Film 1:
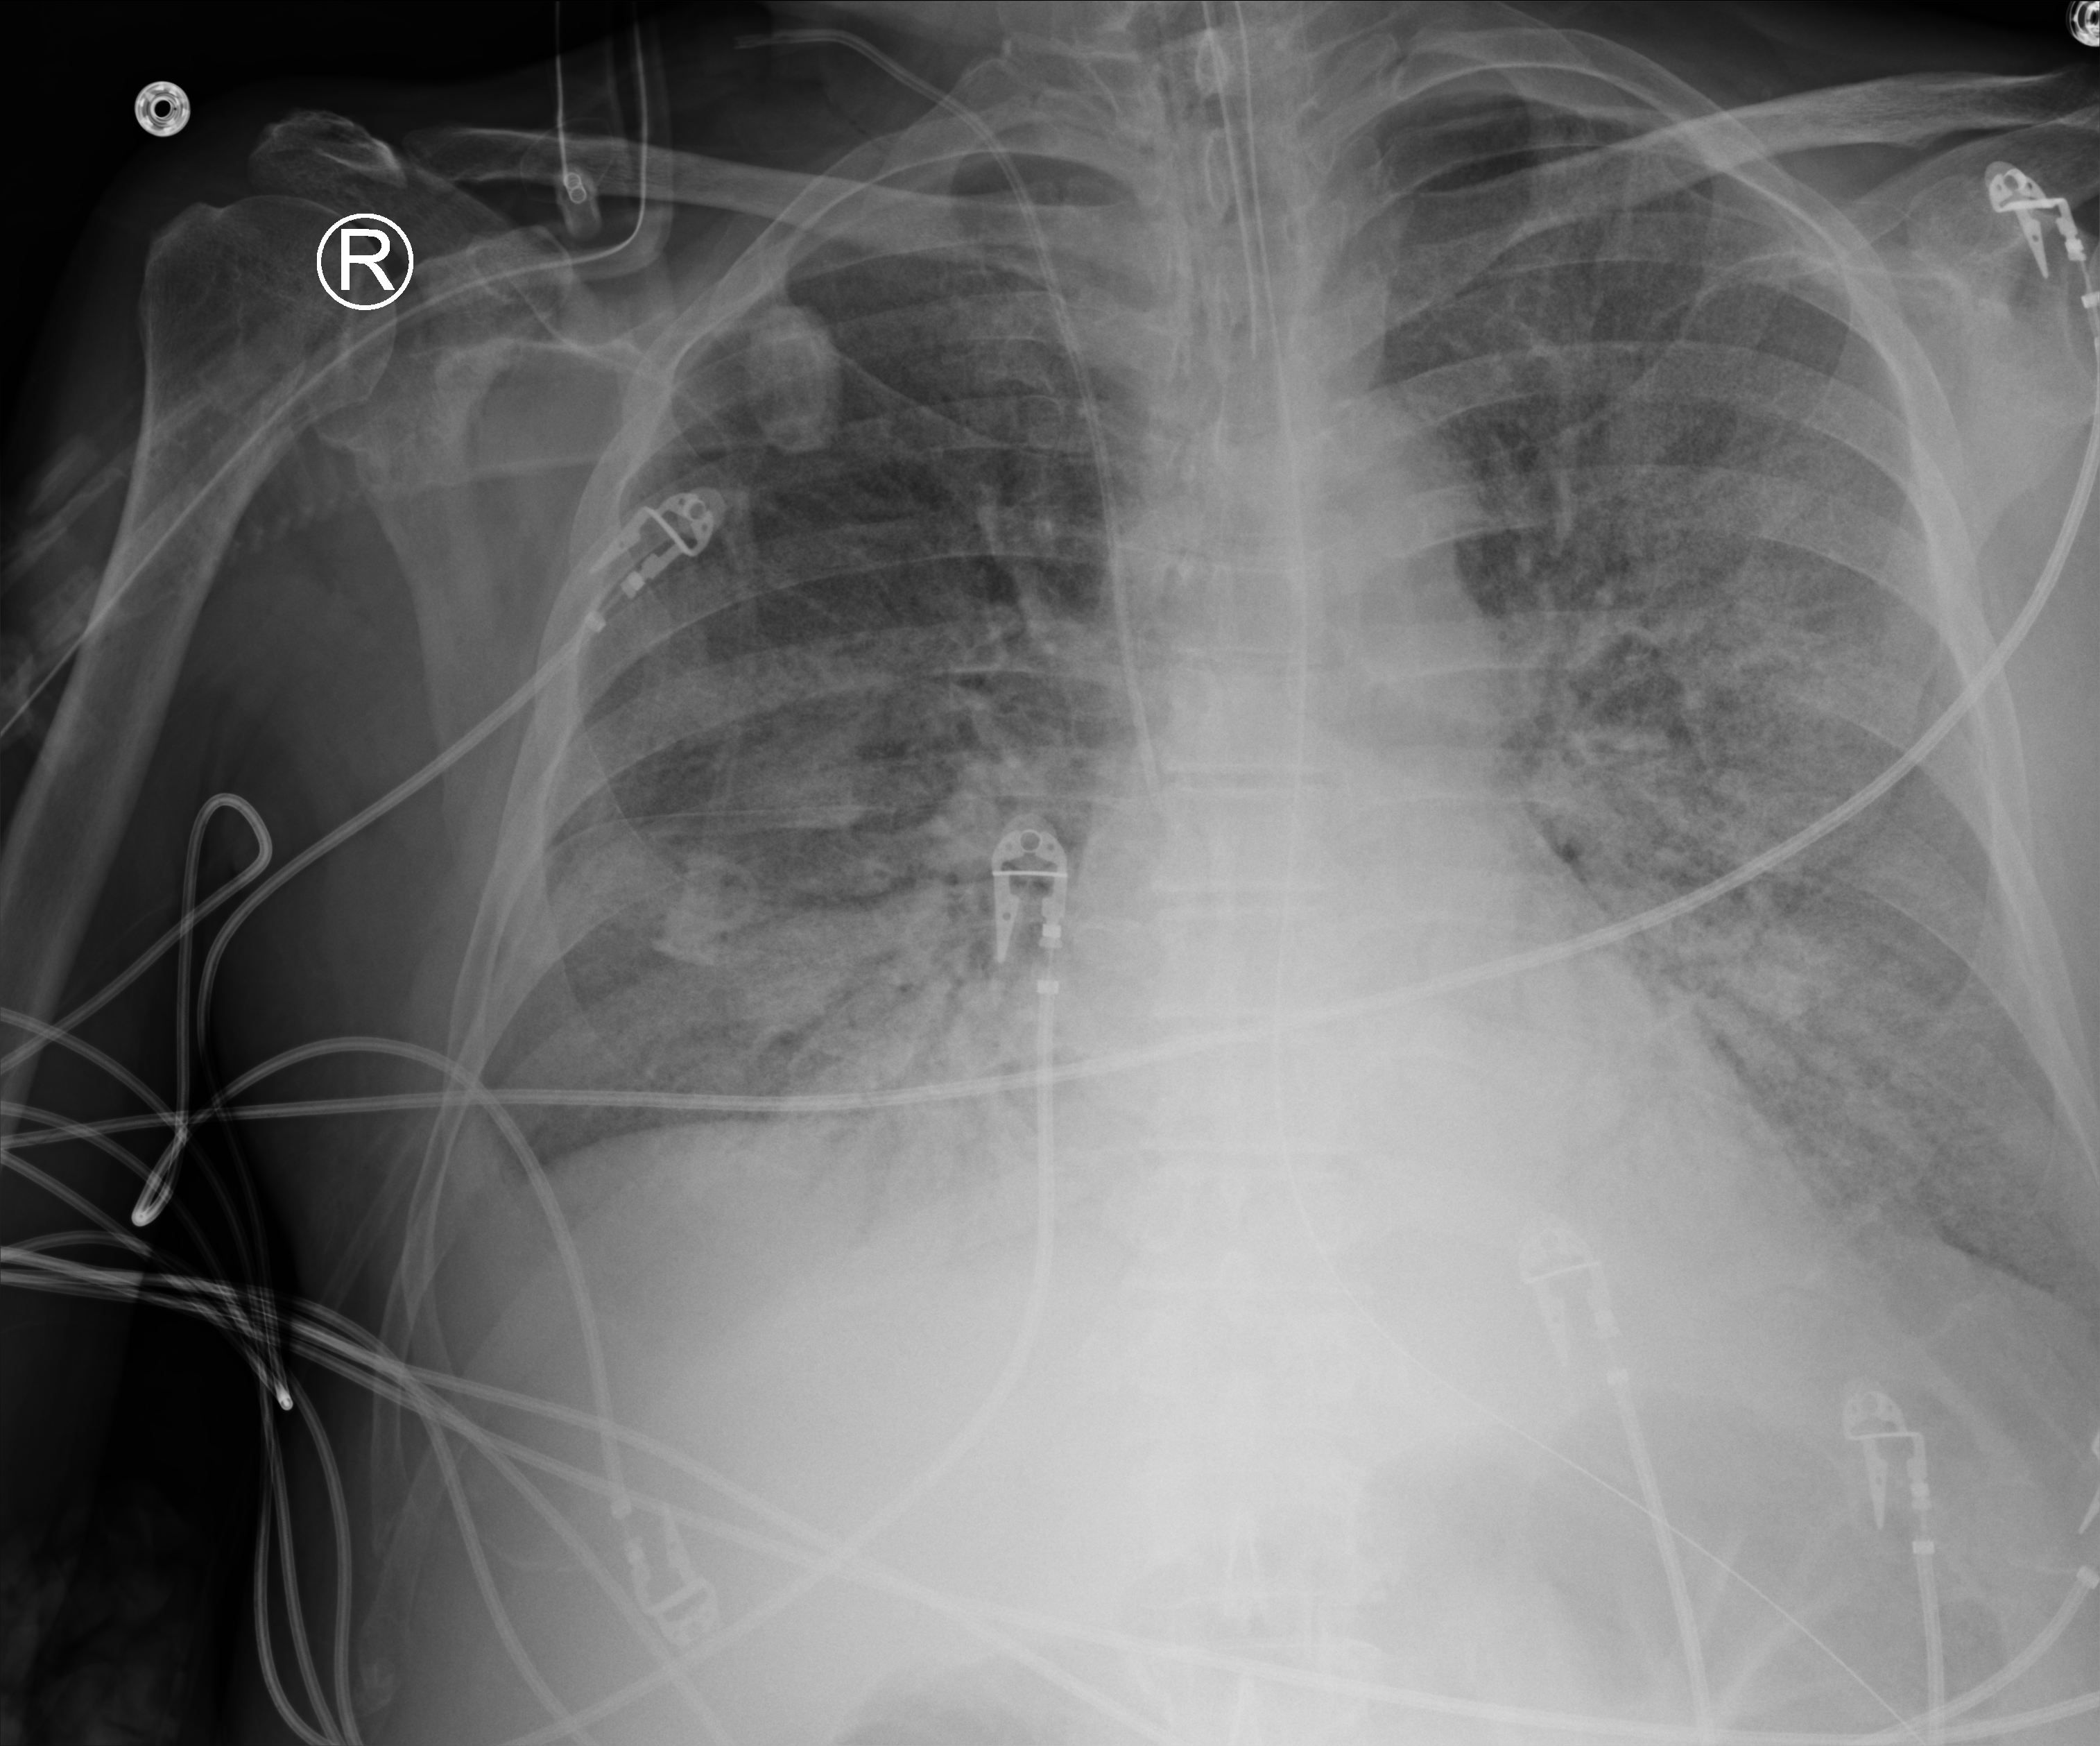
Chest X-ray, frontal view.
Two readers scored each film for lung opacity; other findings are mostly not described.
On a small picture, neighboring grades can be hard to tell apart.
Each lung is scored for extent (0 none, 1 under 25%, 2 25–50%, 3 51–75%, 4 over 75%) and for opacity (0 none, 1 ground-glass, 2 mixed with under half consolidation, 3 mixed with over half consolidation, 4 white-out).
Reader 1: extent right 3, left 3 (total 6); opacity right 3, left 3 (total 6).
Reader 2: extent right 4, left 4 (total 8); opacity right 2, left 2 (total 4).
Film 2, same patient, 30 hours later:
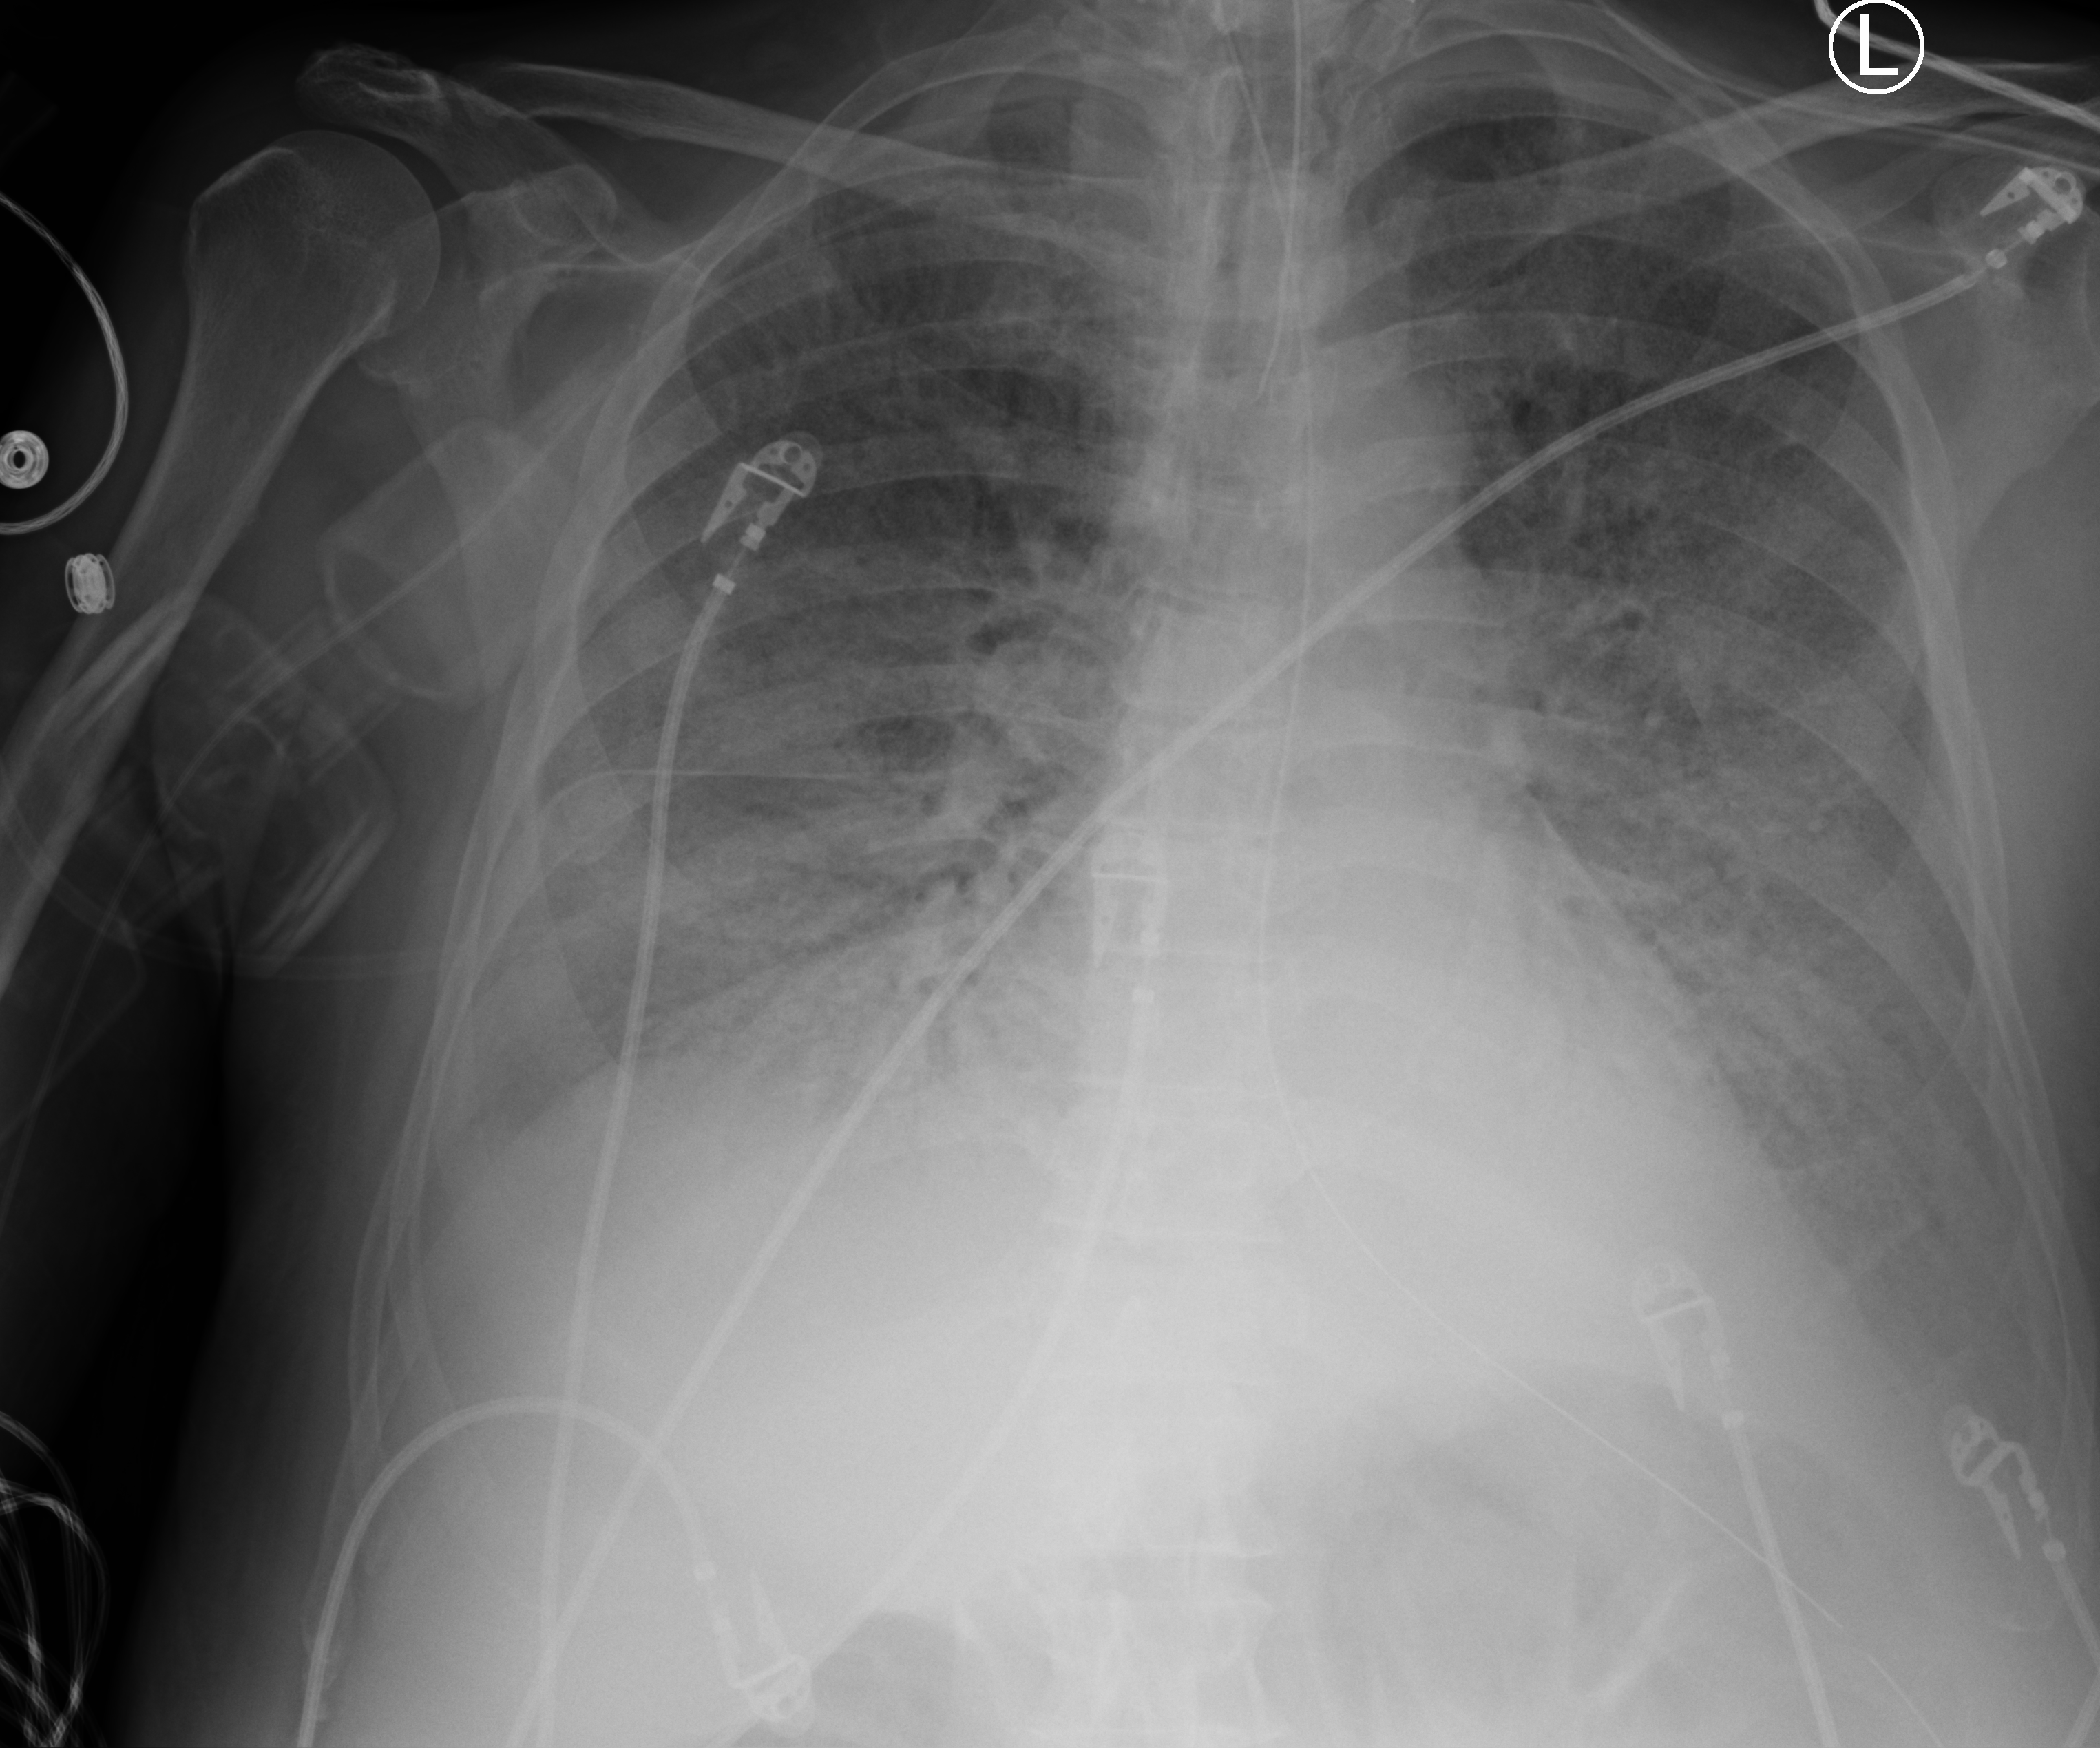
Reader 1: extent right 4, left 4 (total 8); opacity right 3, left 3 (total 6).
Reader 2: extent right 4, left 4 (total 8); opacity right 2, left 2 (total 4).
From the first film to the last, mean total extent rose from 7 to 8 of 8.